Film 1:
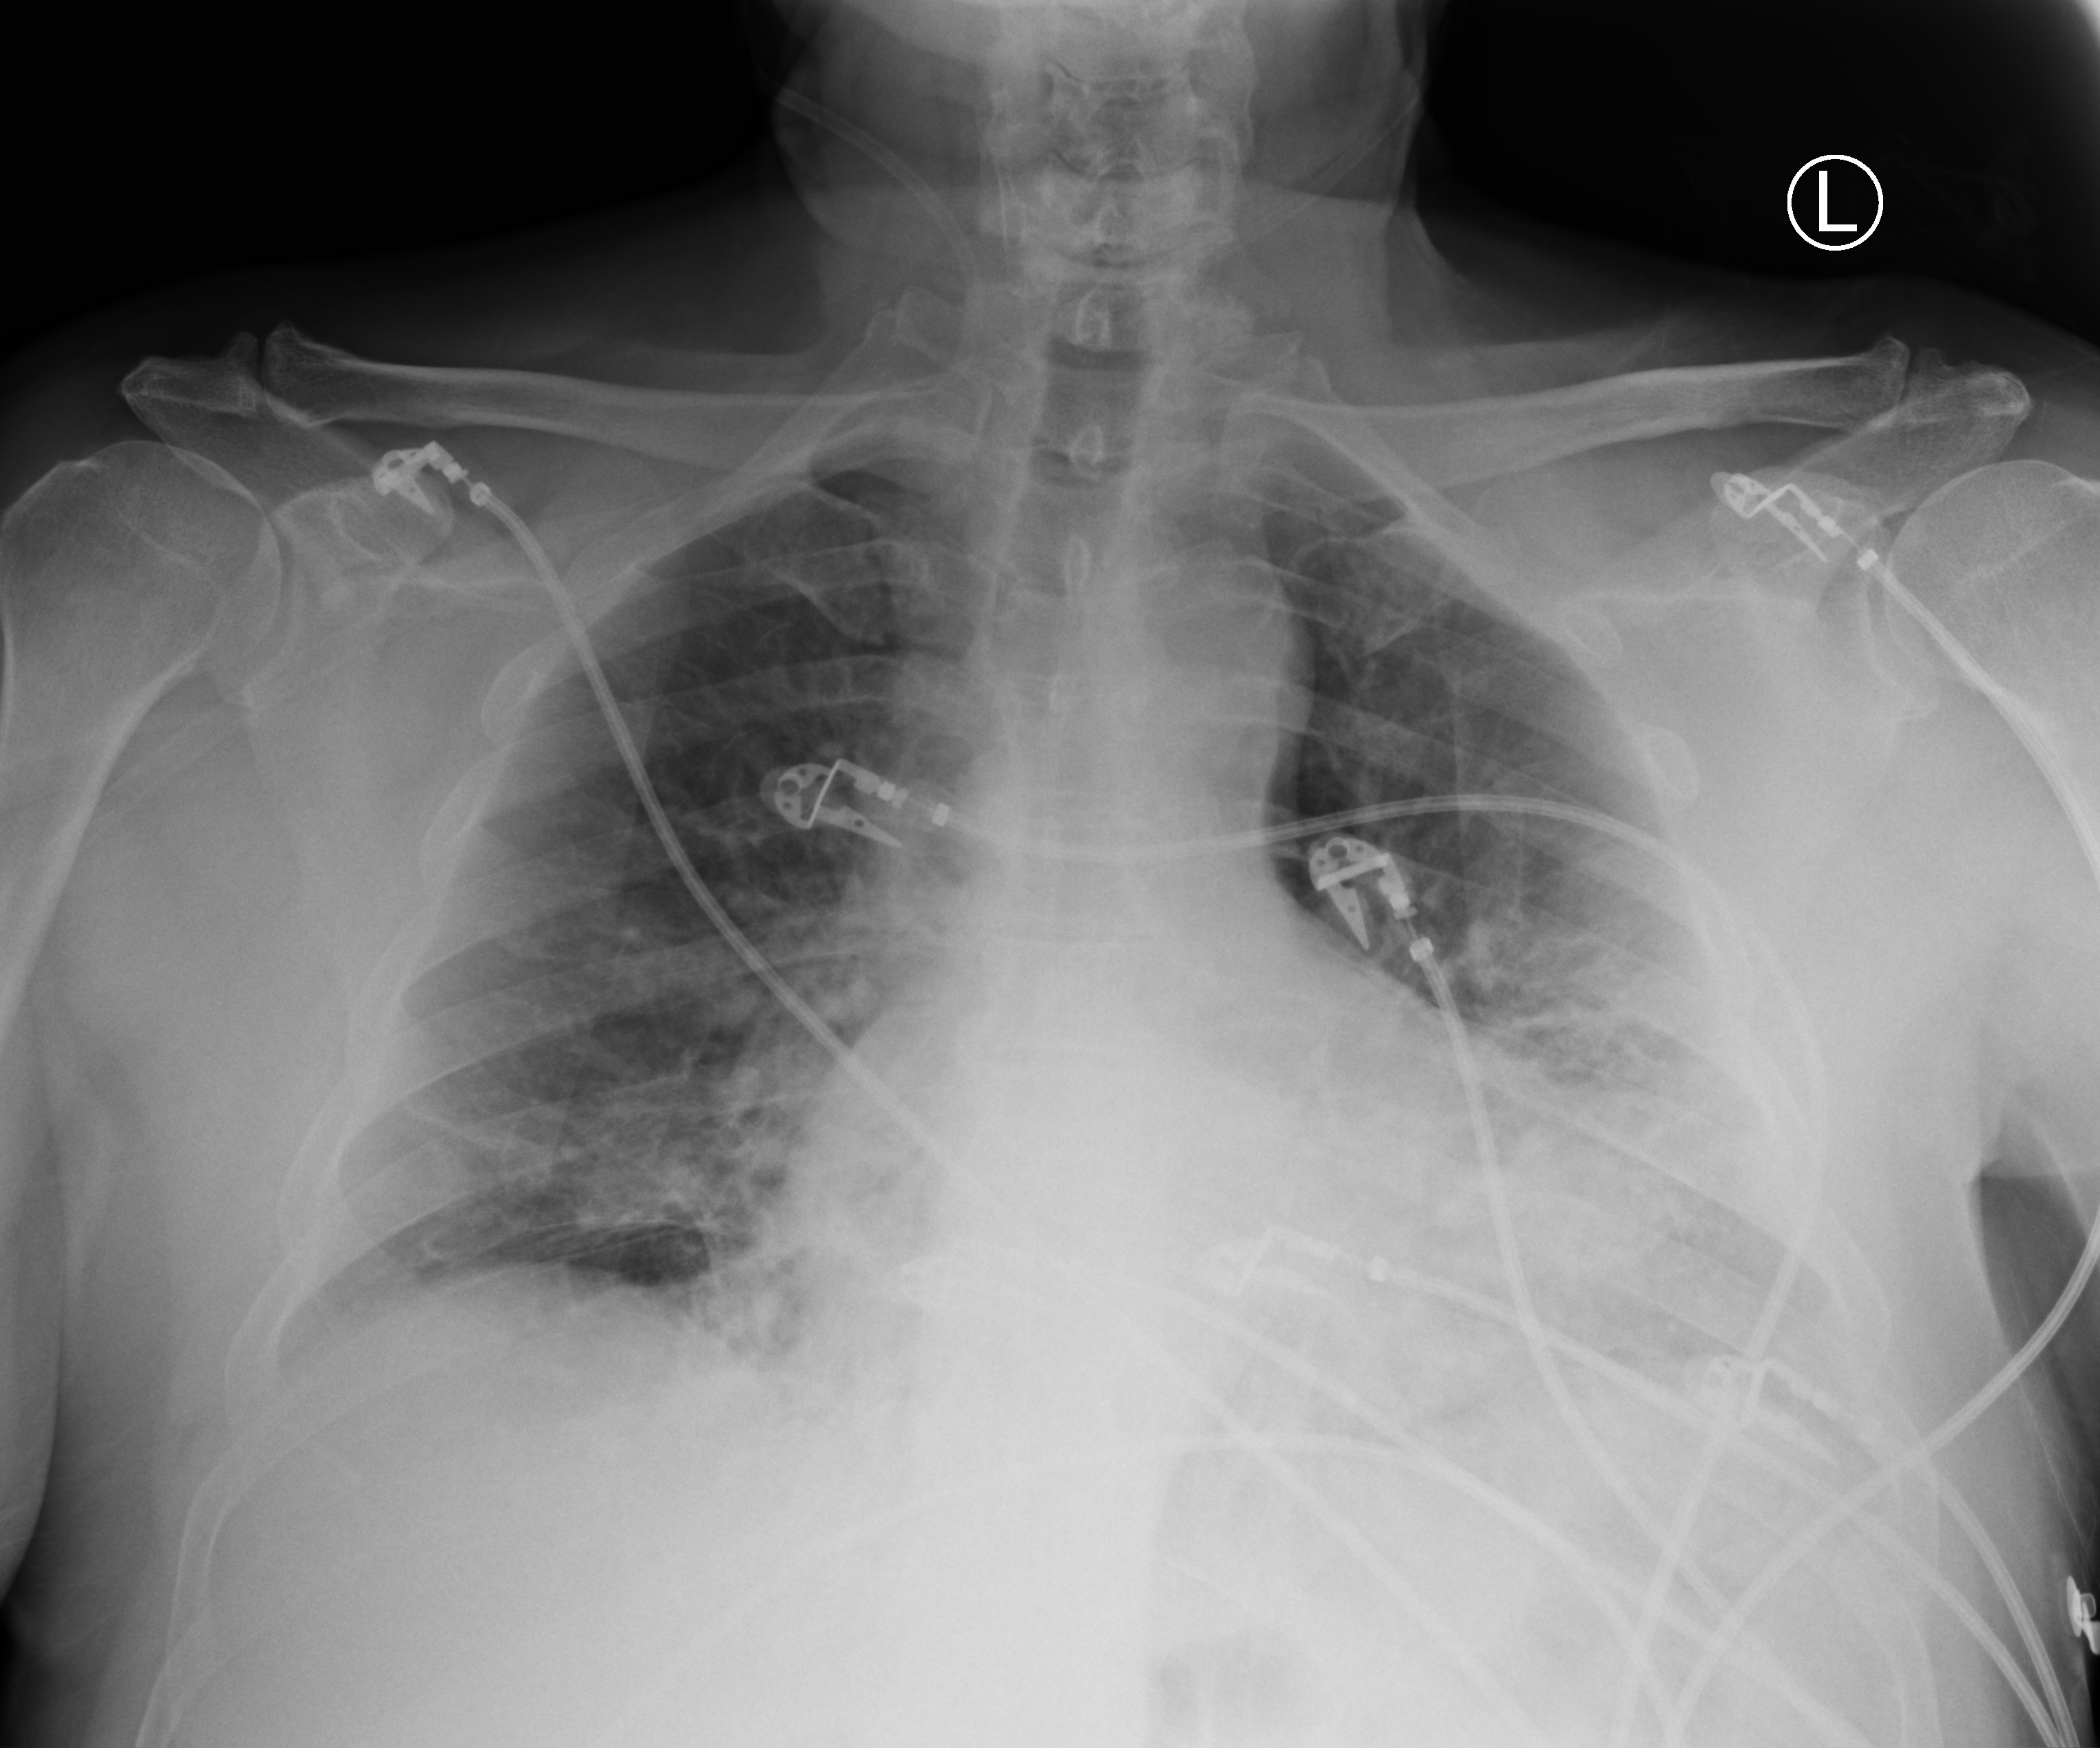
Frontal chest film.
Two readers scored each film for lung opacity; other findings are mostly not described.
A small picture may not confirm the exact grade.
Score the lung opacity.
Right lung: one reader saw mixed opacity, mostly ground-glass, involving under 25%; the other saw ground-glass opacity, involving under 25%. Left lung: one reader saw mixed opacity, mostly ground-glass, involving 51–75%; the other saw mixed opacity, mostly consolidation, involving 25–50%.
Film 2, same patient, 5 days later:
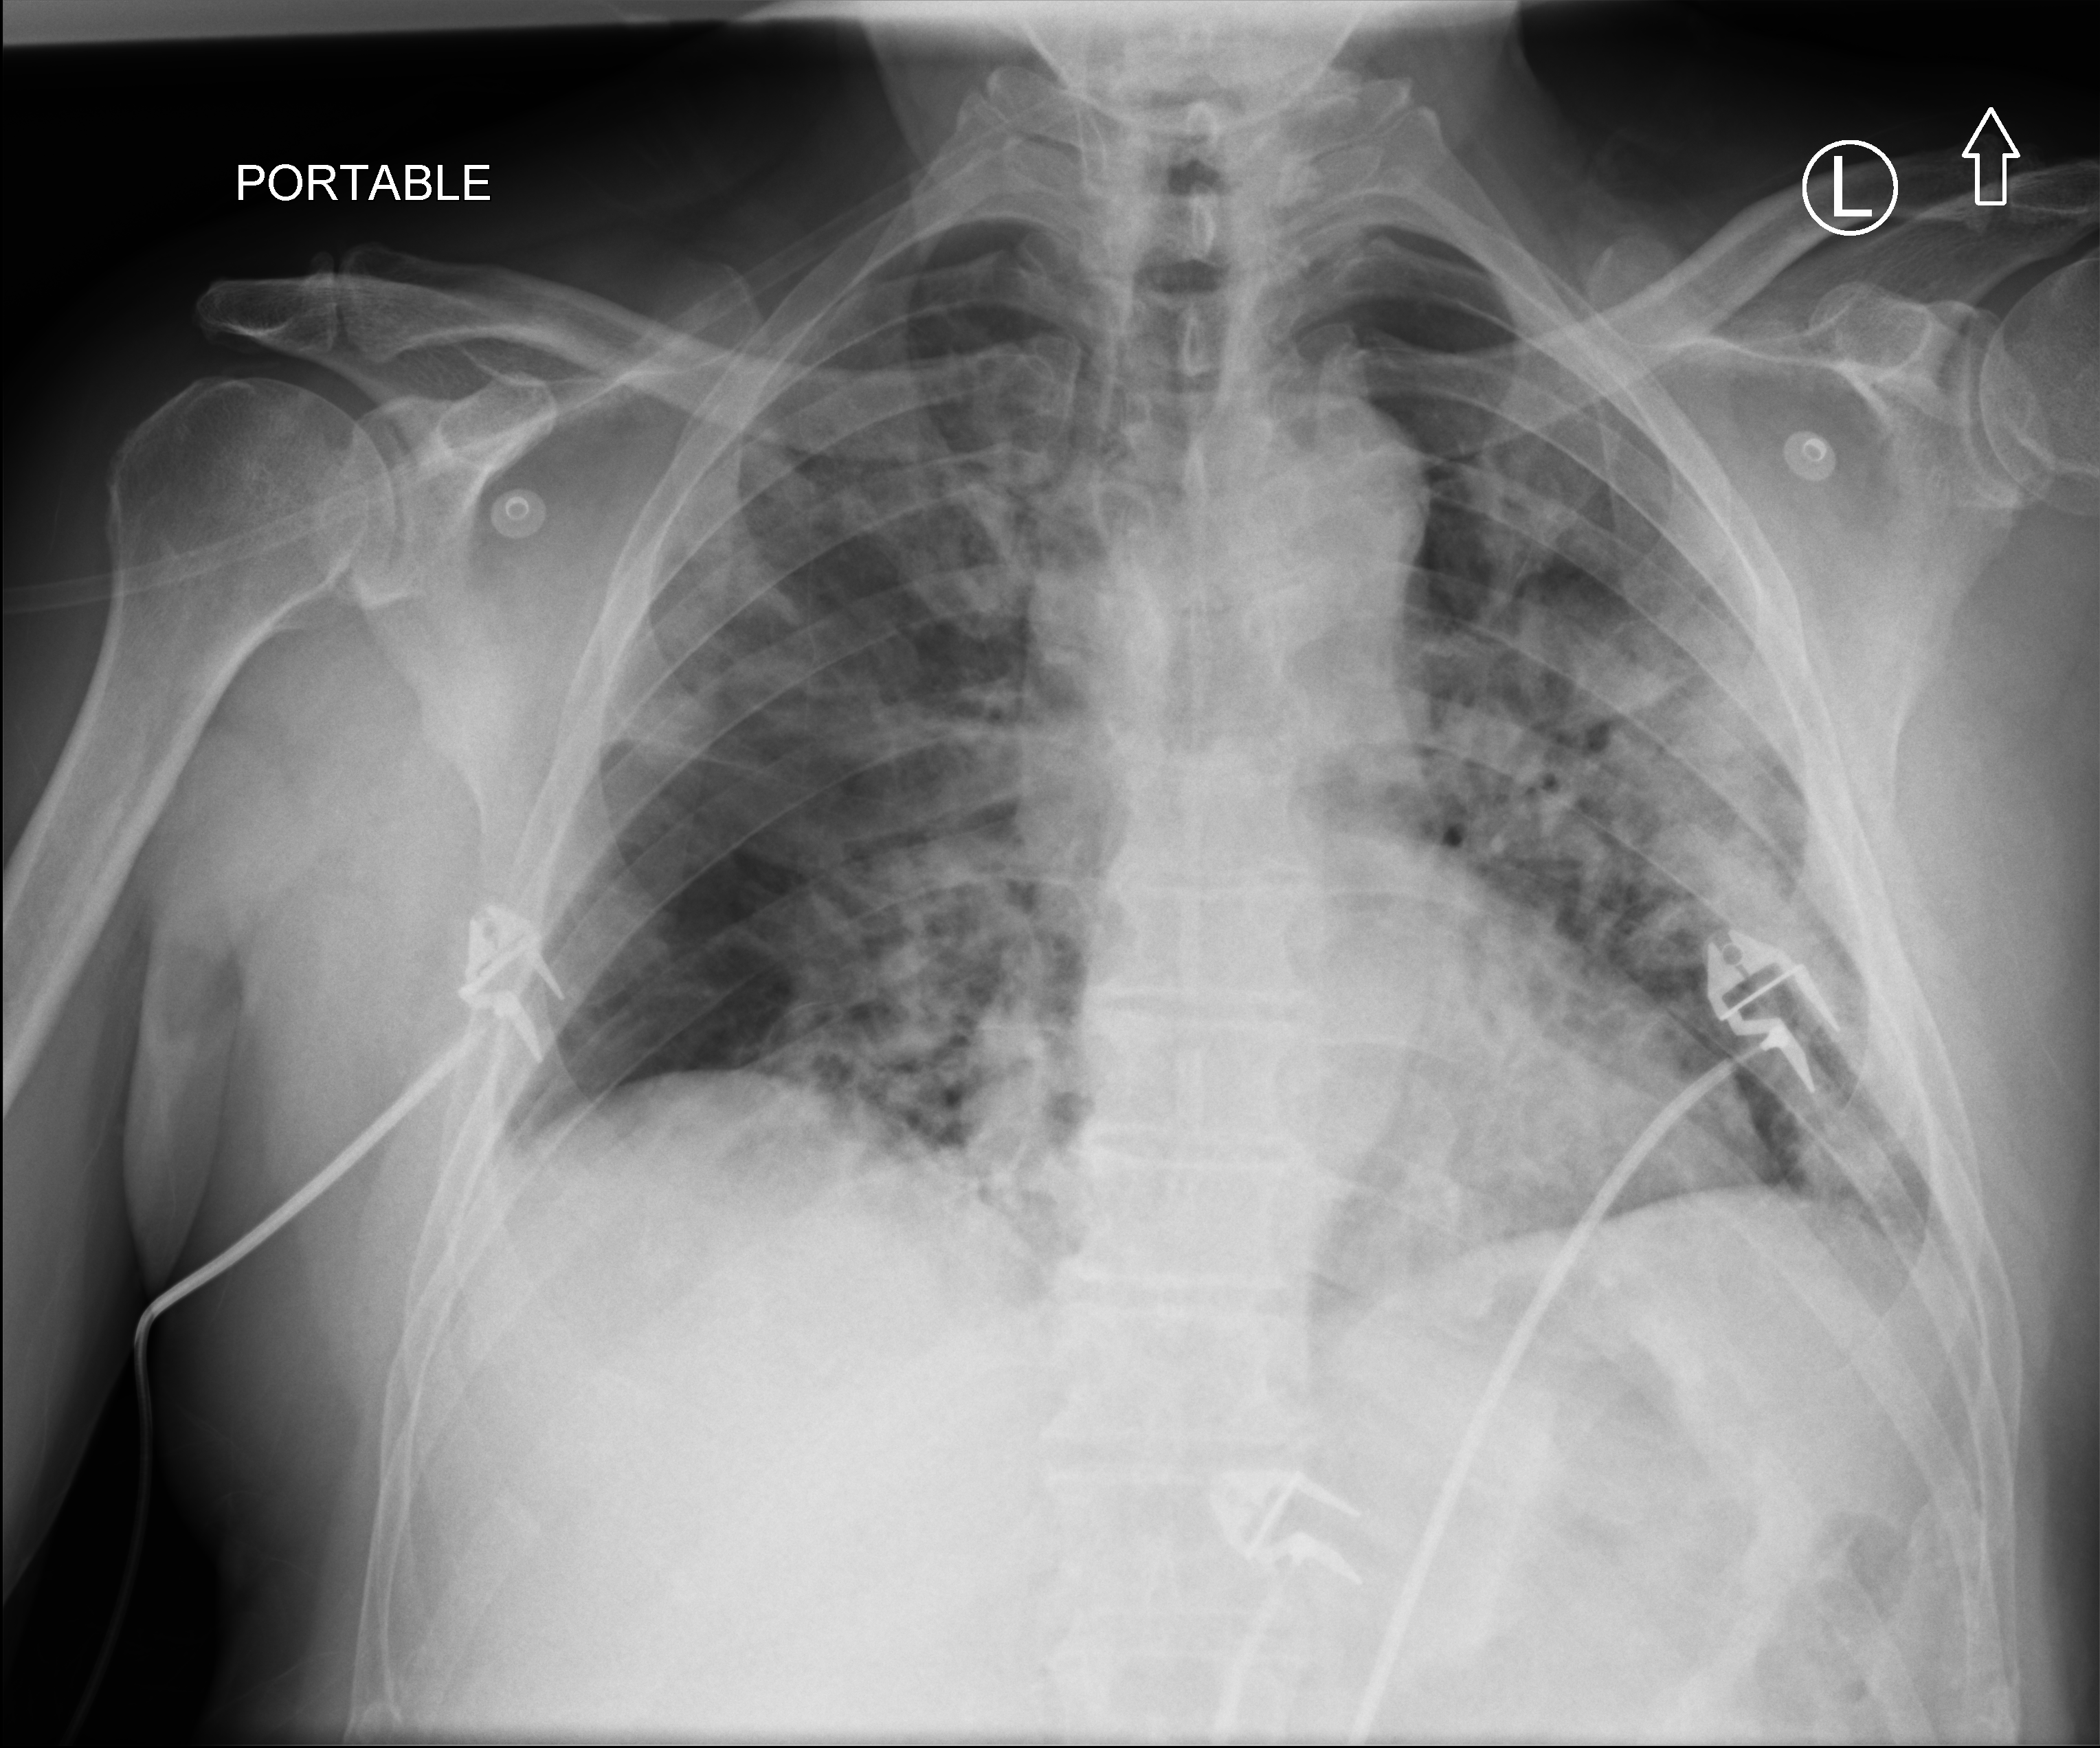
Right lung: one reader saw mixed opacity, mostly ground-glass, involving 51–75%; the other saw mixed opacity, mostly consolidation, involving 51–75%. Left lung: mixed opacity, mostly consolidation, involving 51–100% (readers differ).
Mean total extent rose from 3.5 of 8 on the first film to 6.5 on the last.